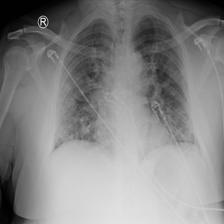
Frontal chest radiograph.
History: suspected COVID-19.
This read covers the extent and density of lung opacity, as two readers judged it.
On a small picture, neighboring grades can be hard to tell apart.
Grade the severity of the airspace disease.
Right lung: one reader saw mixed opacity, mostly ground-glass, involving 51–75%; the other saw mixed opacity, mostly consolidation, involving 25–50%. Left lung: one reader saw ground-glass opacity, involving 25–50%; the other saw mixed opacity, mostly ground-glass, involving 25–50%.